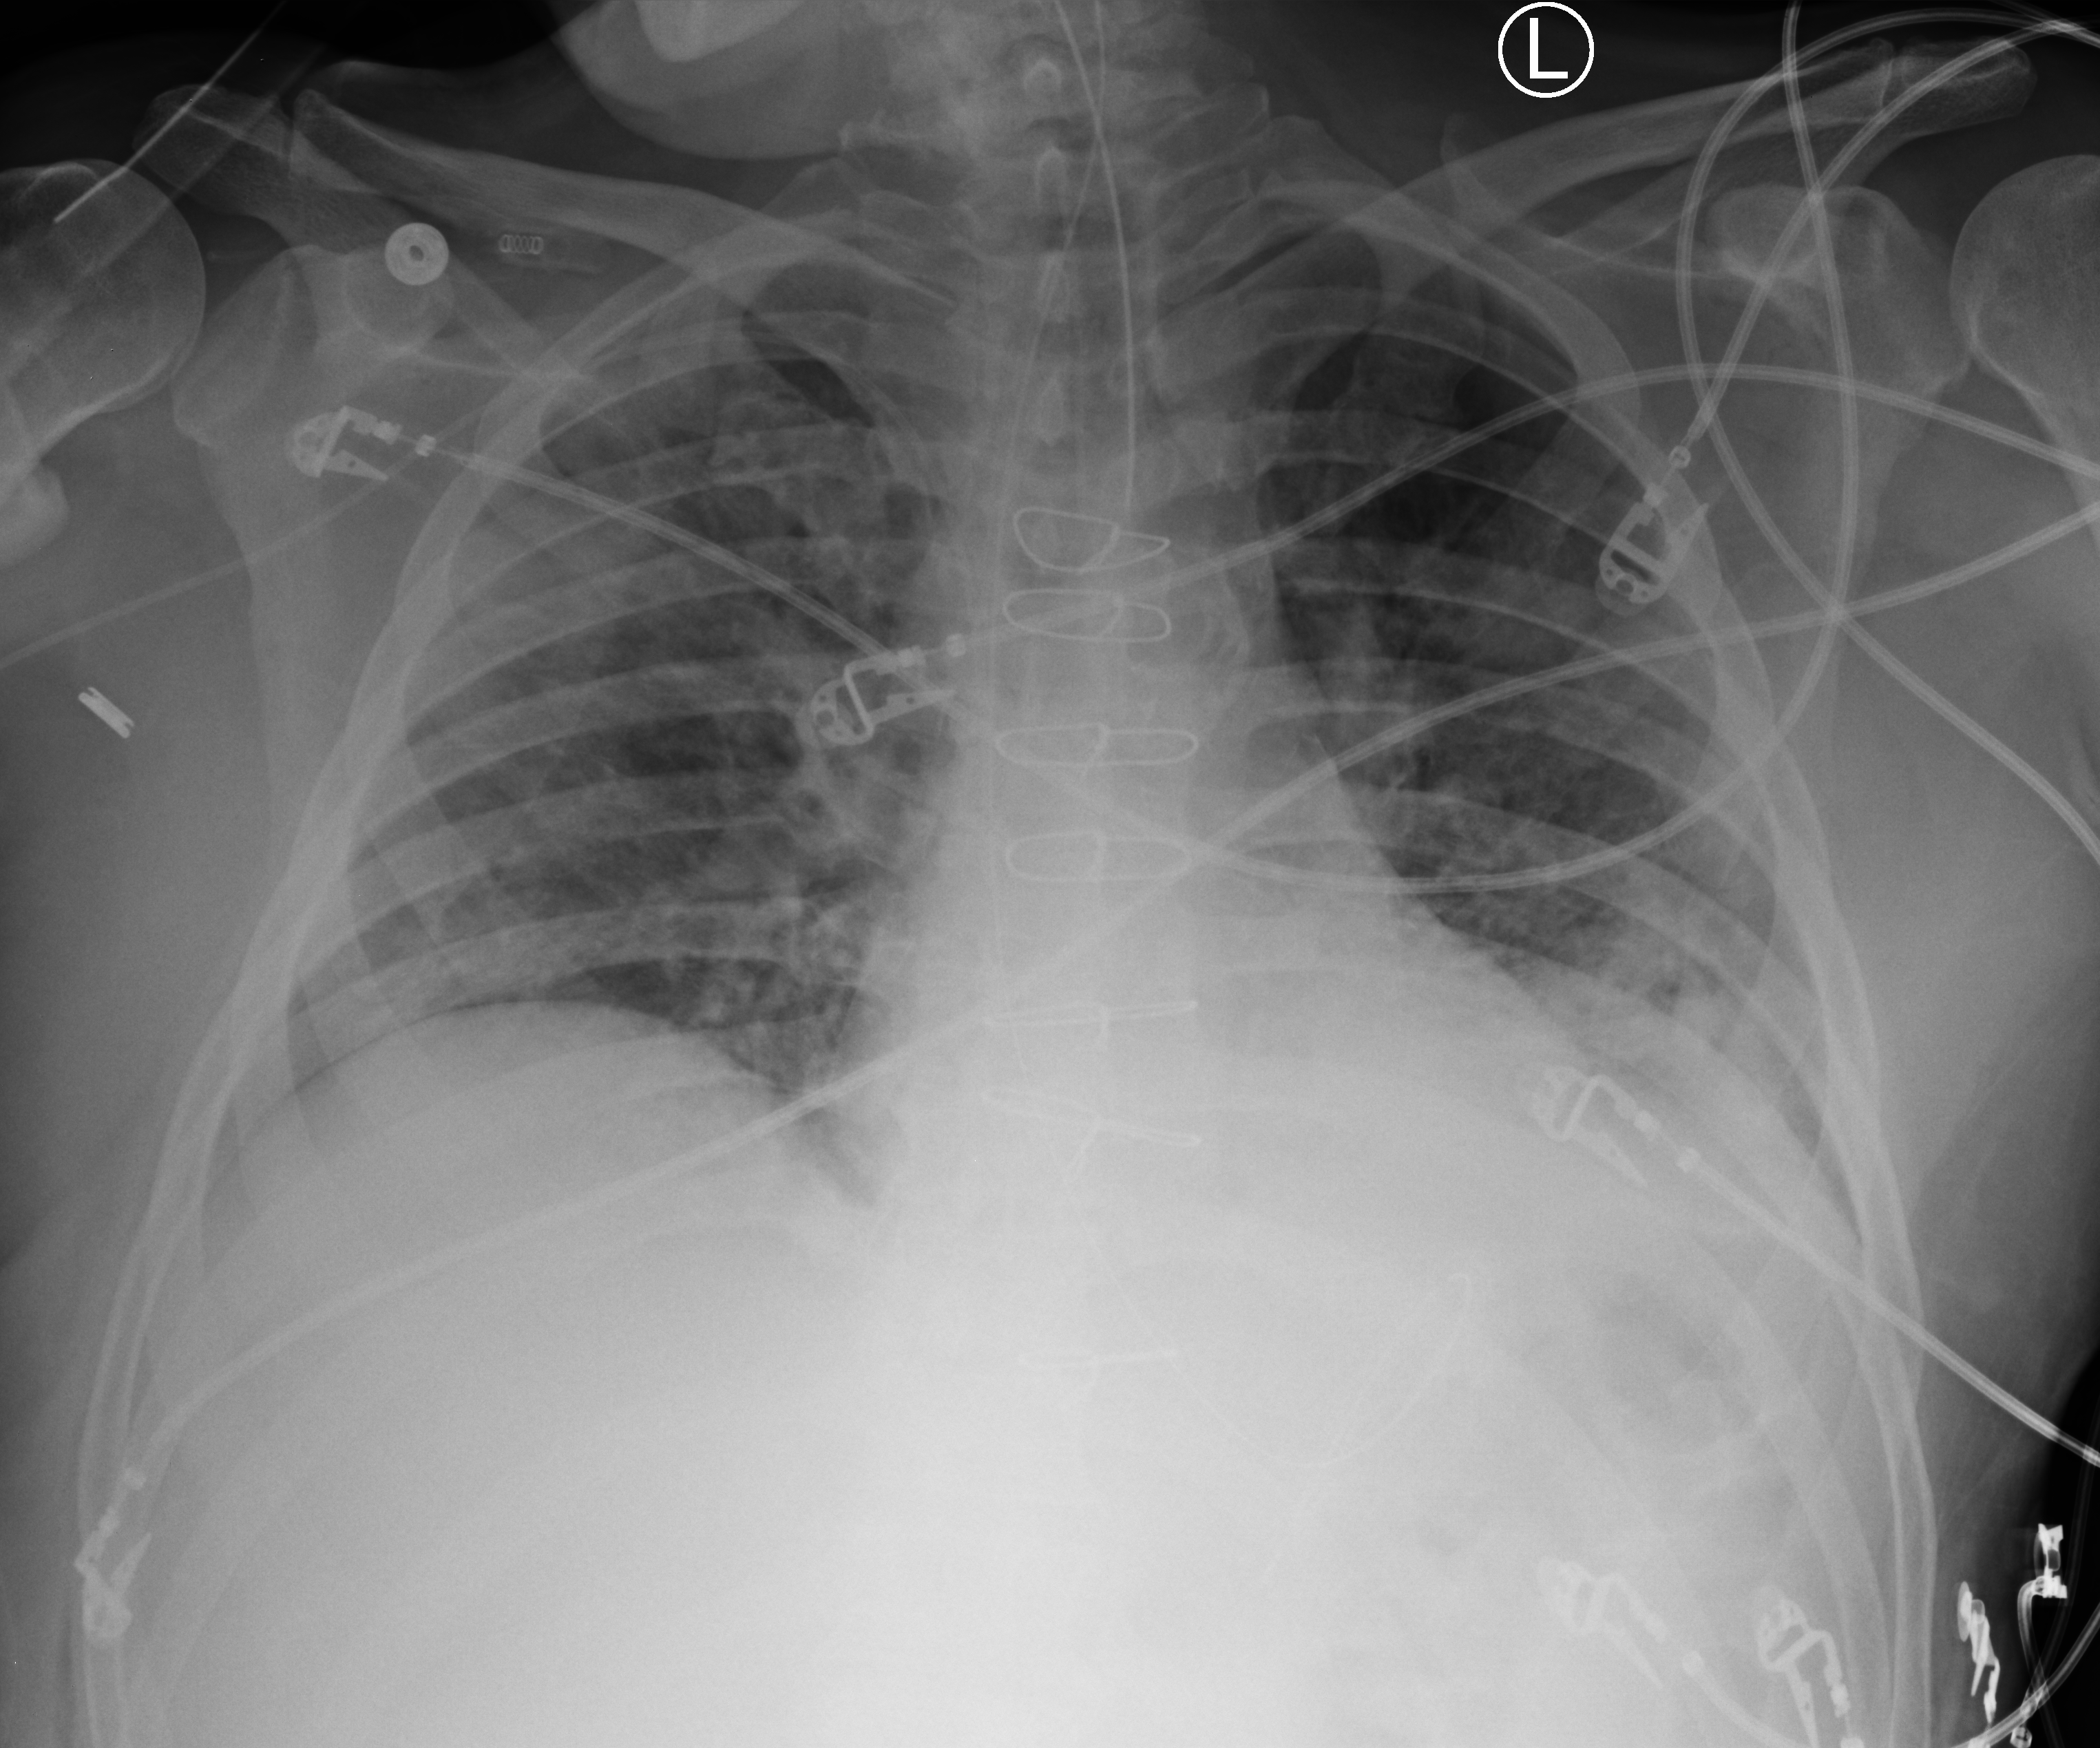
Frontal chest radiograph.
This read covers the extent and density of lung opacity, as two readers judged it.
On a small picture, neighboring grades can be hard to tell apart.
Right lung: ground-glass opacity, involving 25–75% (readers differ). Left lung: mixed opacity, mostly ground-glass, involving 25–50%.